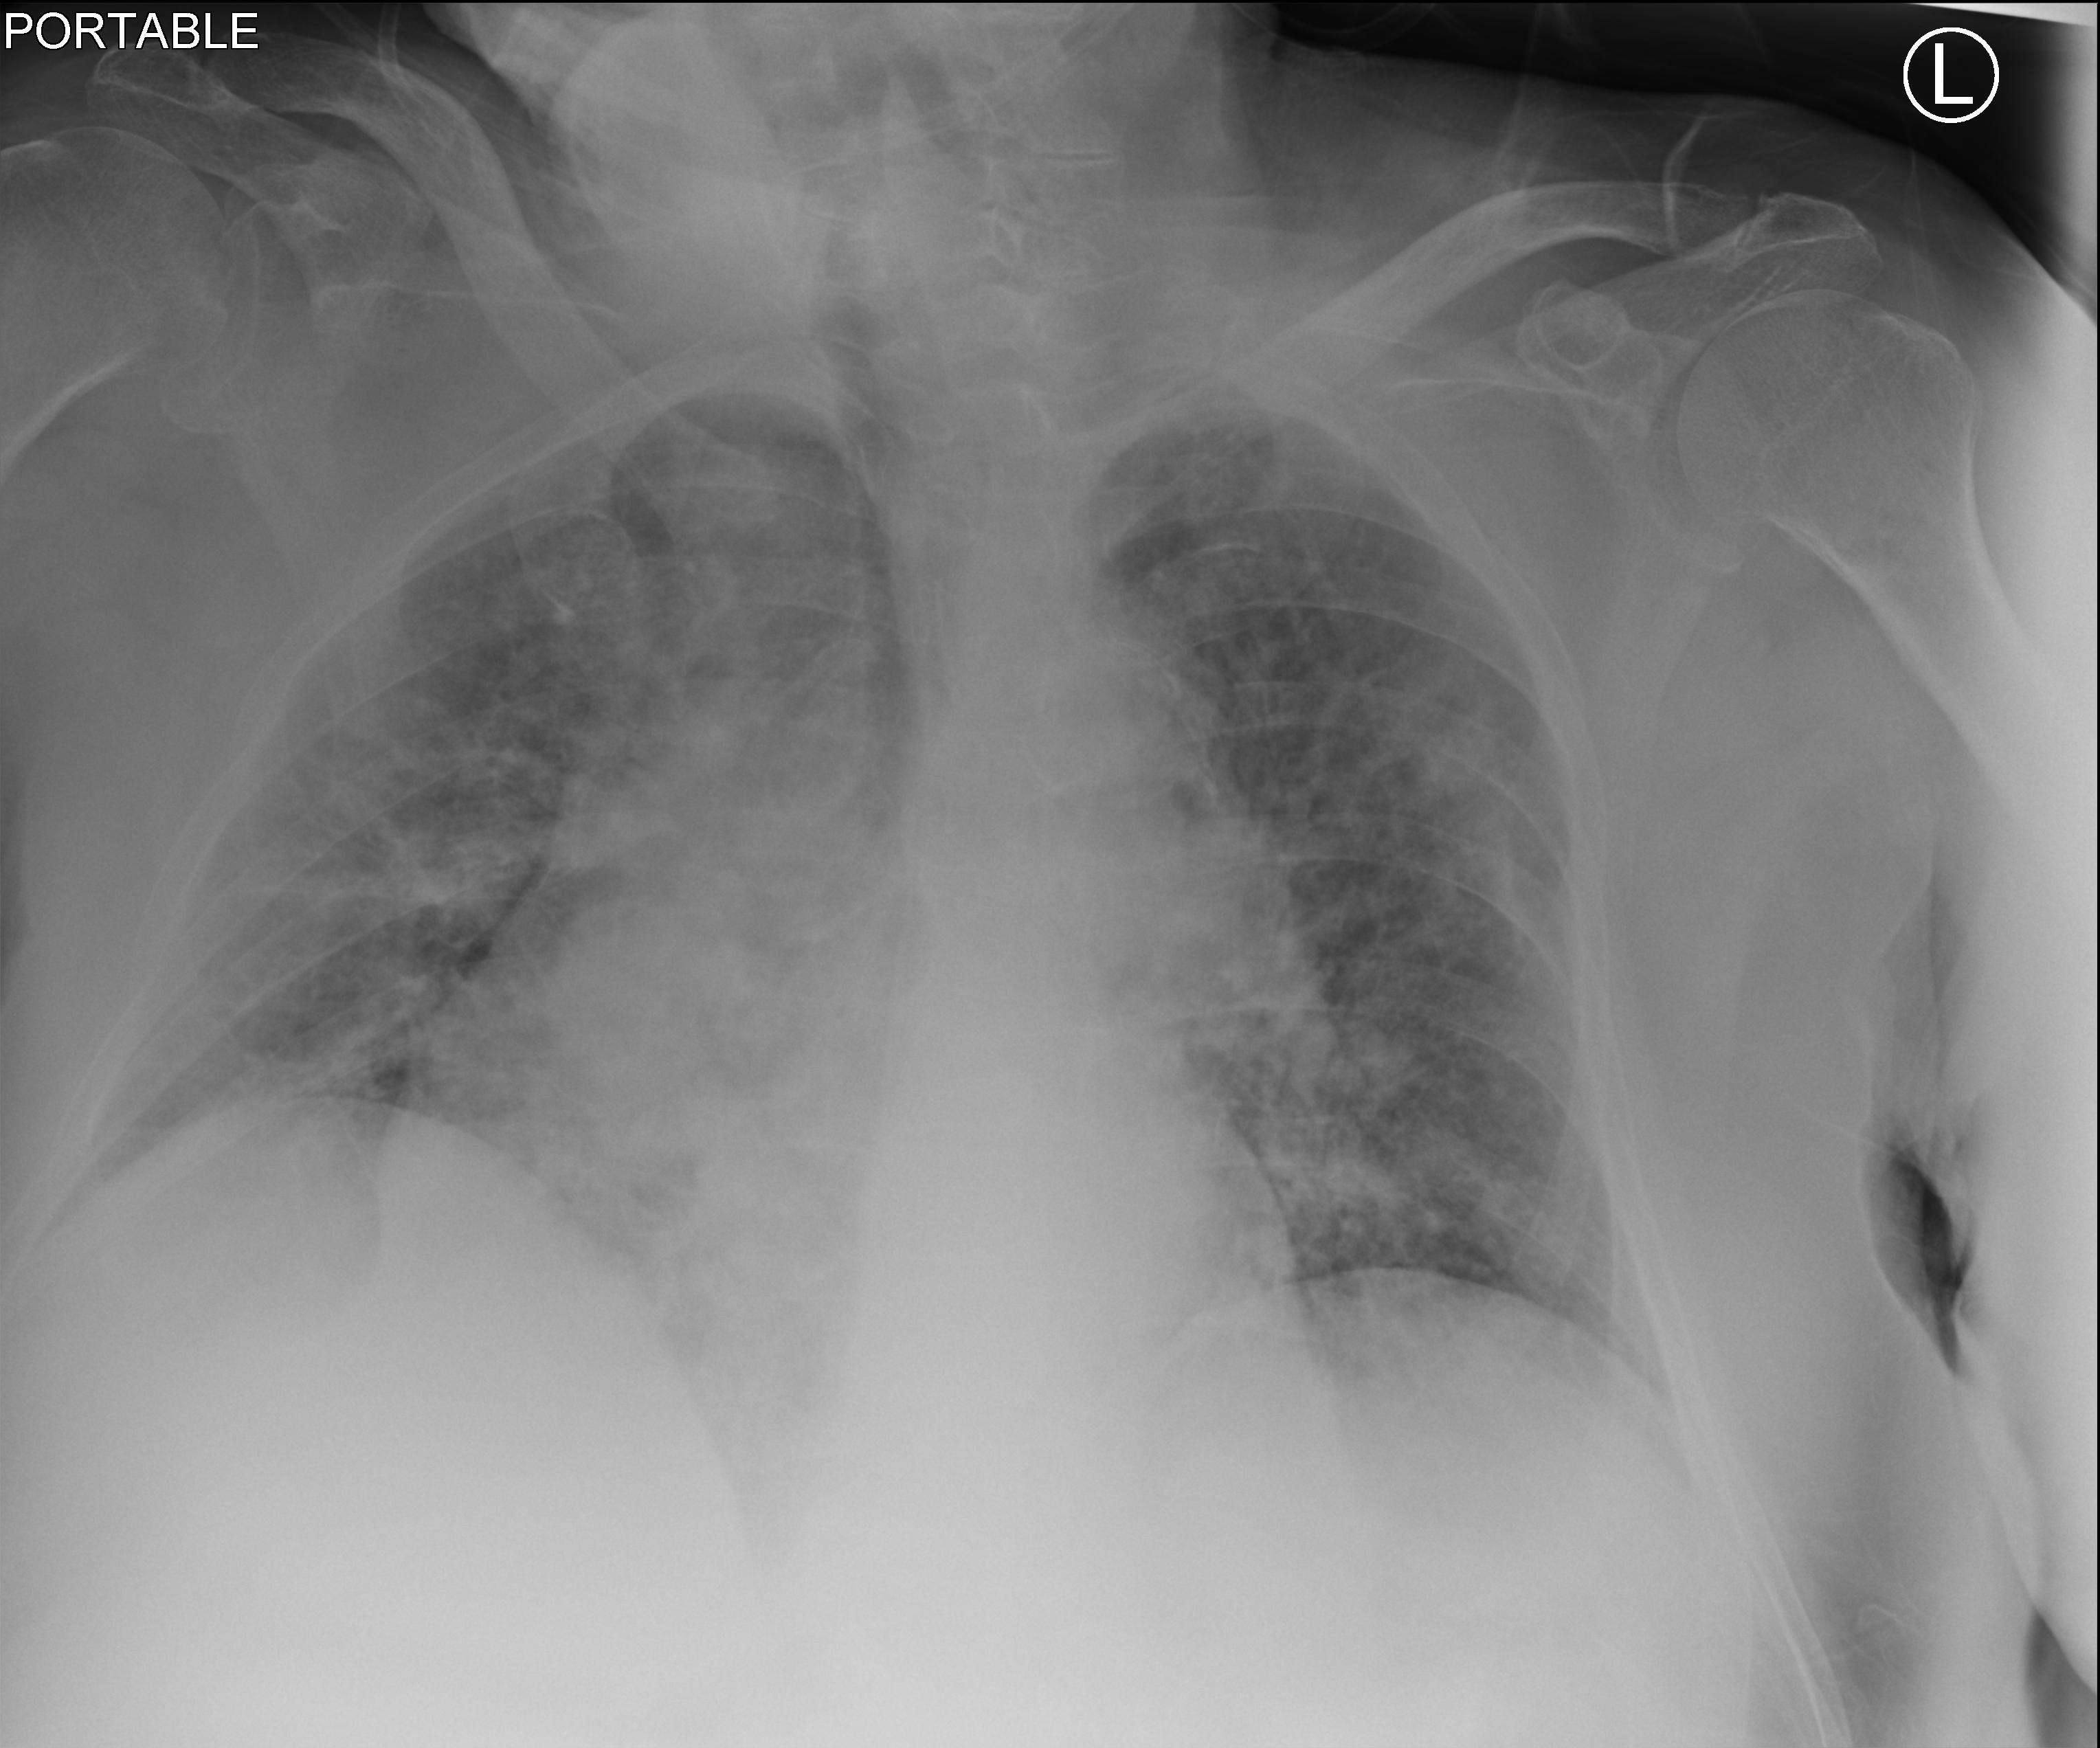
Chest X-ray, frontal view.
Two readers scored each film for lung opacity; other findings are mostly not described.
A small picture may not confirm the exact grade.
Right lung: mixed opacity, mostly ground-glass, involving over 75%. Left lung: mixed opacity, mostly ground-glass, involving over 75%.